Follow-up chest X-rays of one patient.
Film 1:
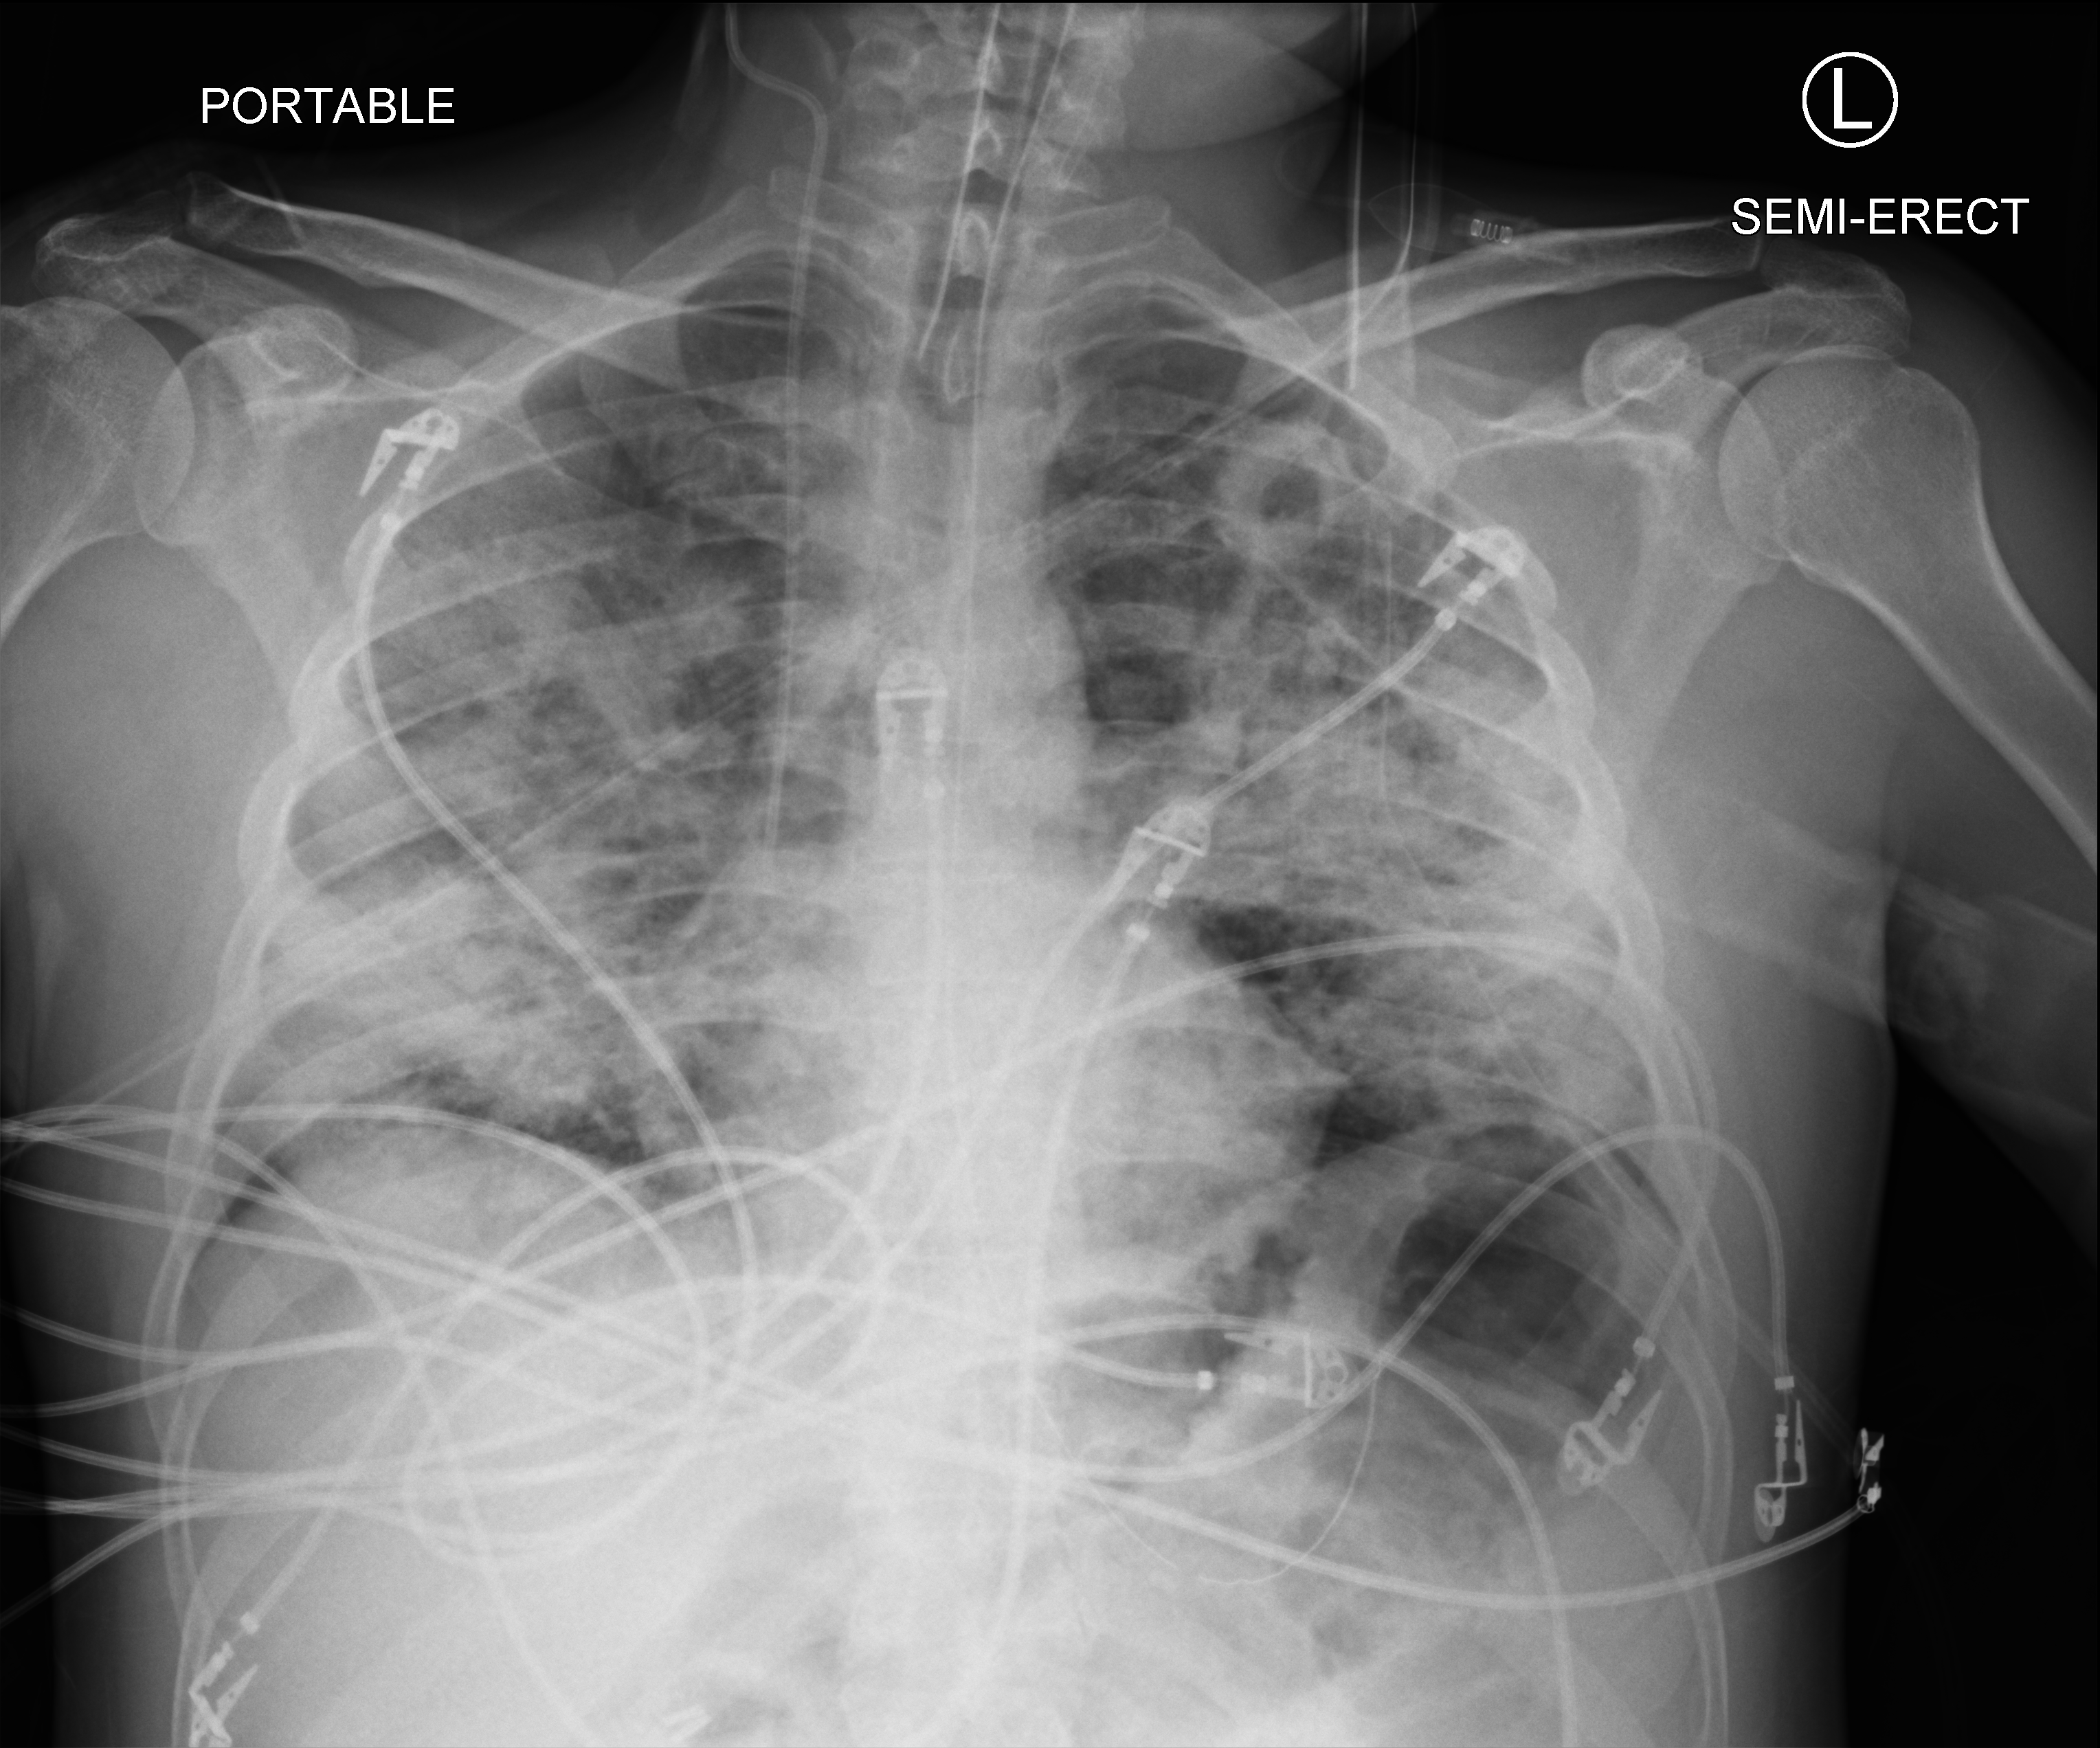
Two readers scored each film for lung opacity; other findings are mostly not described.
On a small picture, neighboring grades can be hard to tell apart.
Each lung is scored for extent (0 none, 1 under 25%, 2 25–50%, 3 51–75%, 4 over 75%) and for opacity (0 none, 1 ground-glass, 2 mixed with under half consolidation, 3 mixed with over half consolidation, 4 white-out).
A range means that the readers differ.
Right lung extent 3–4, opacity 3; left lung extent 3–4, opacity 3. Mean totals: extent 7 of 8, opacity 6 of 8.
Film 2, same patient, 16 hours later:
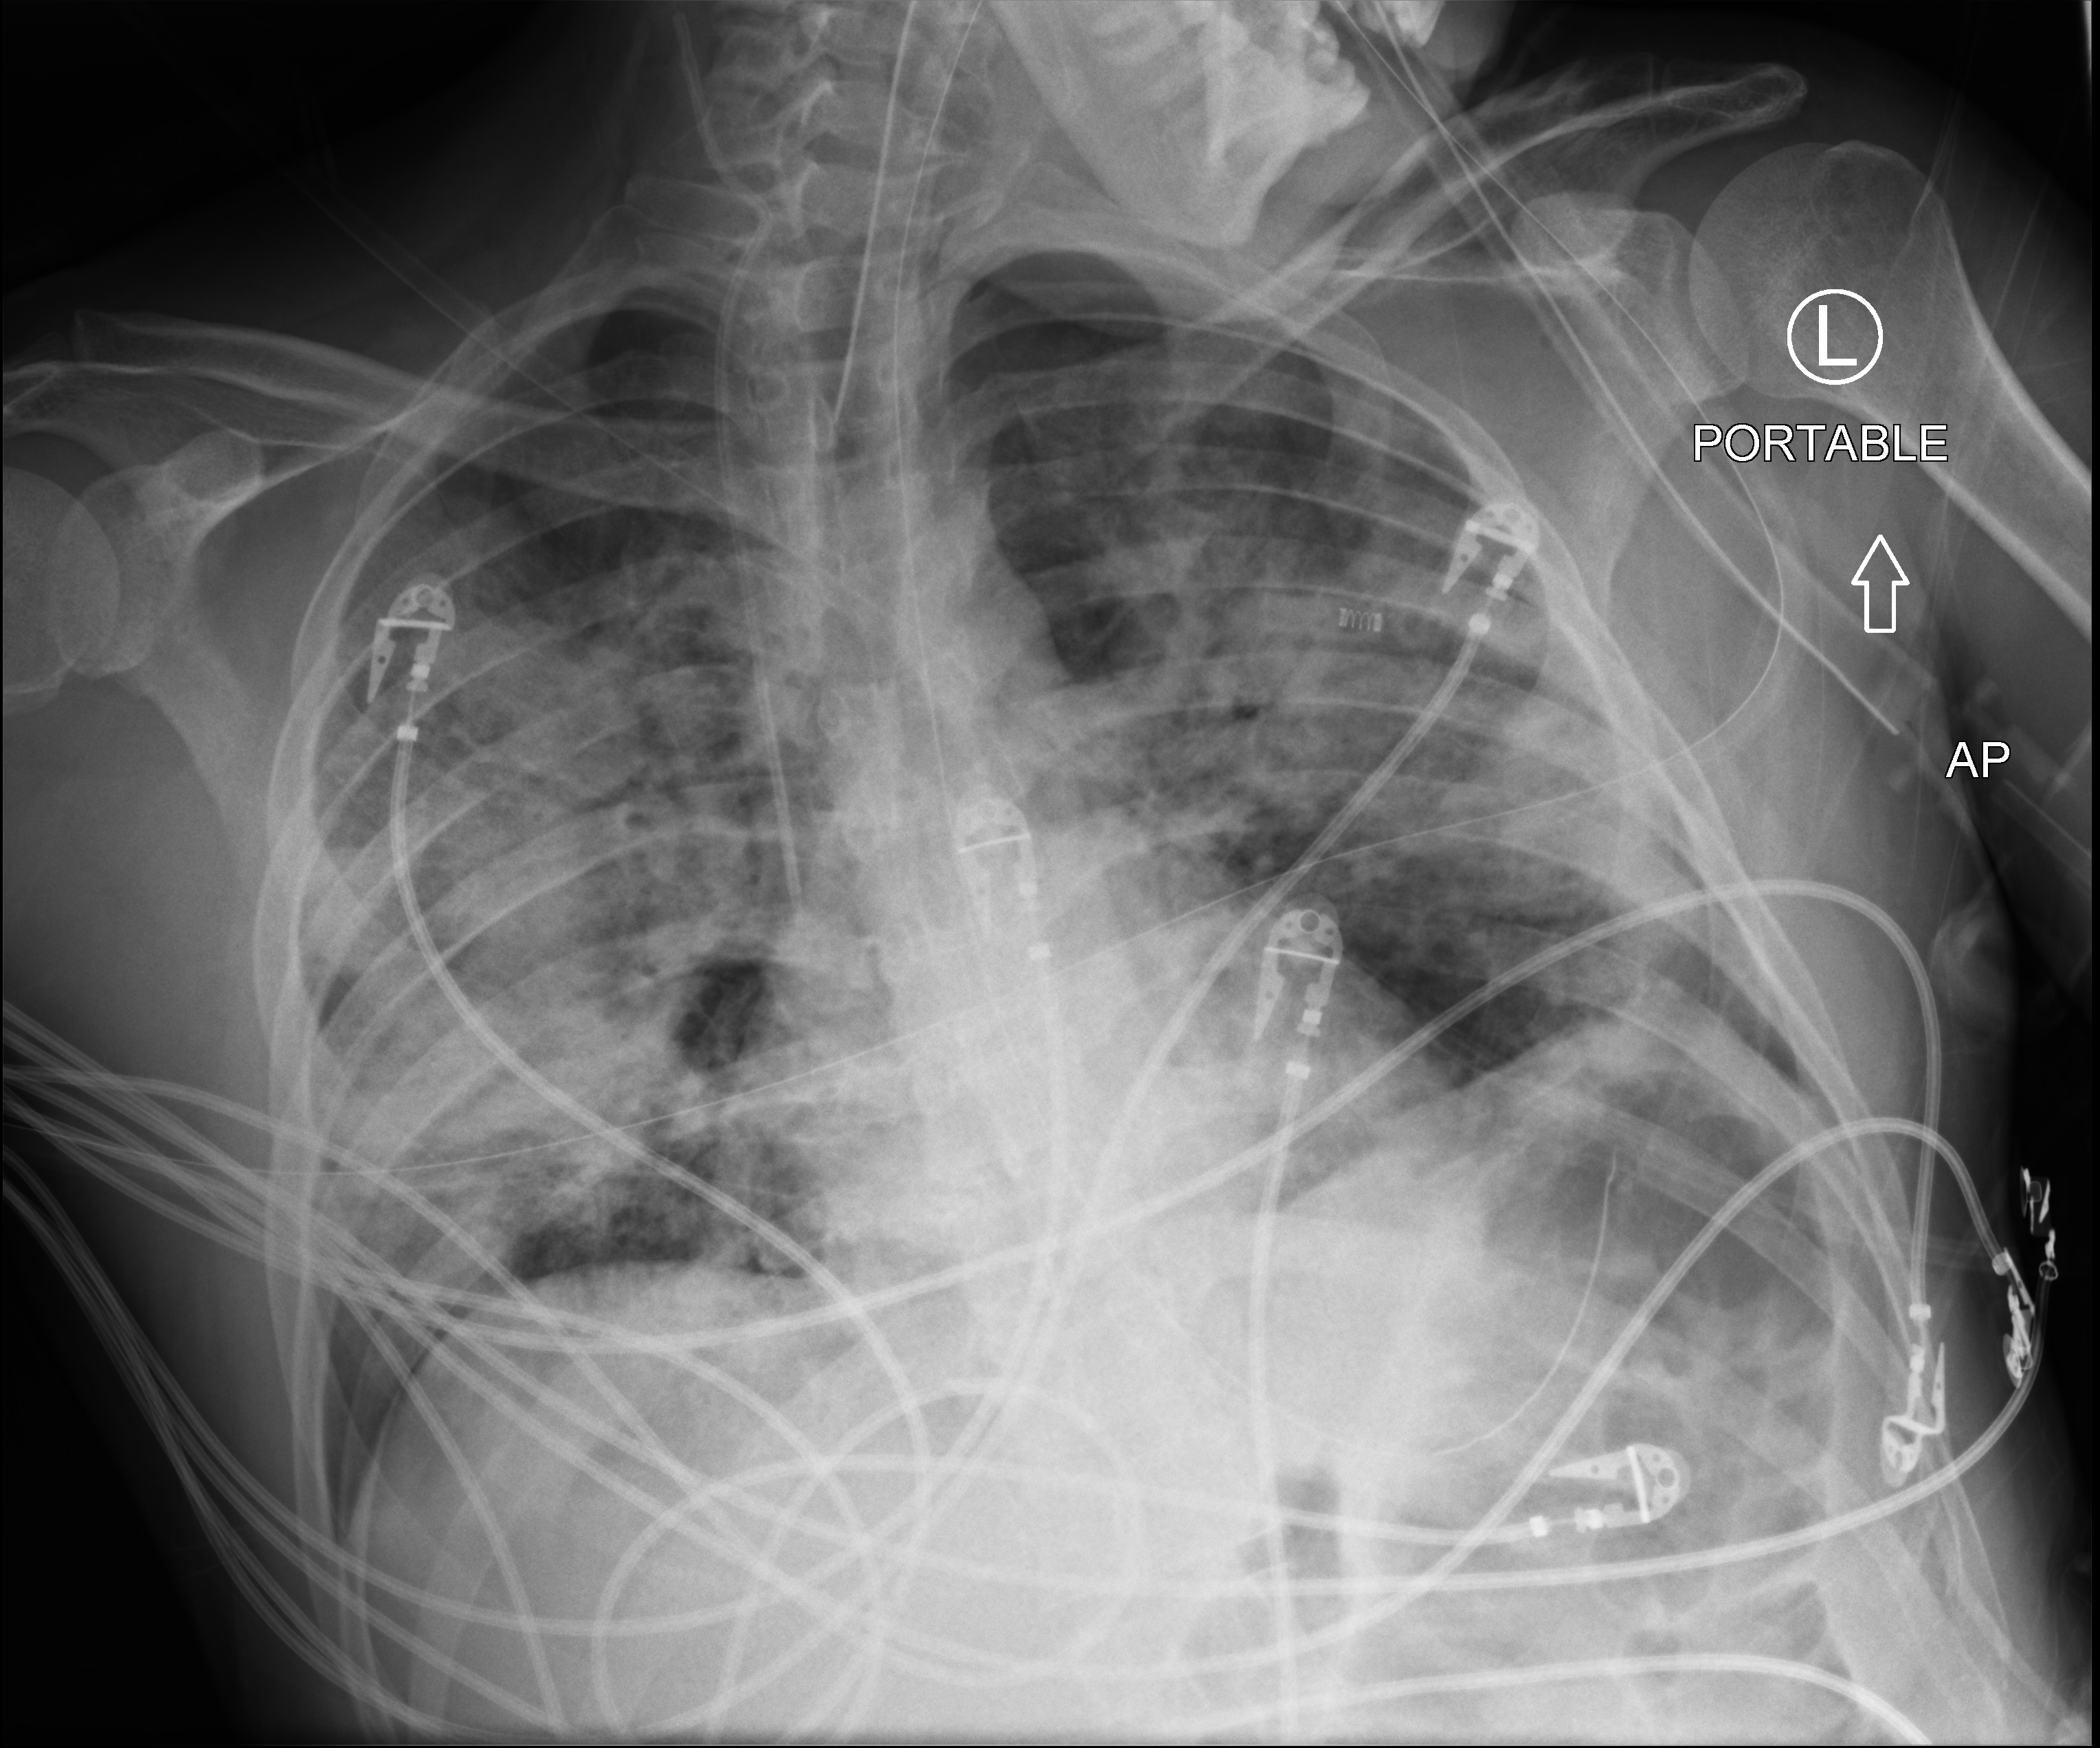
Right lung extent 4, opacity 3; left lung extent 4, opacity 3. Mean totals: extent 8 of 8, opacity 6 of 8.
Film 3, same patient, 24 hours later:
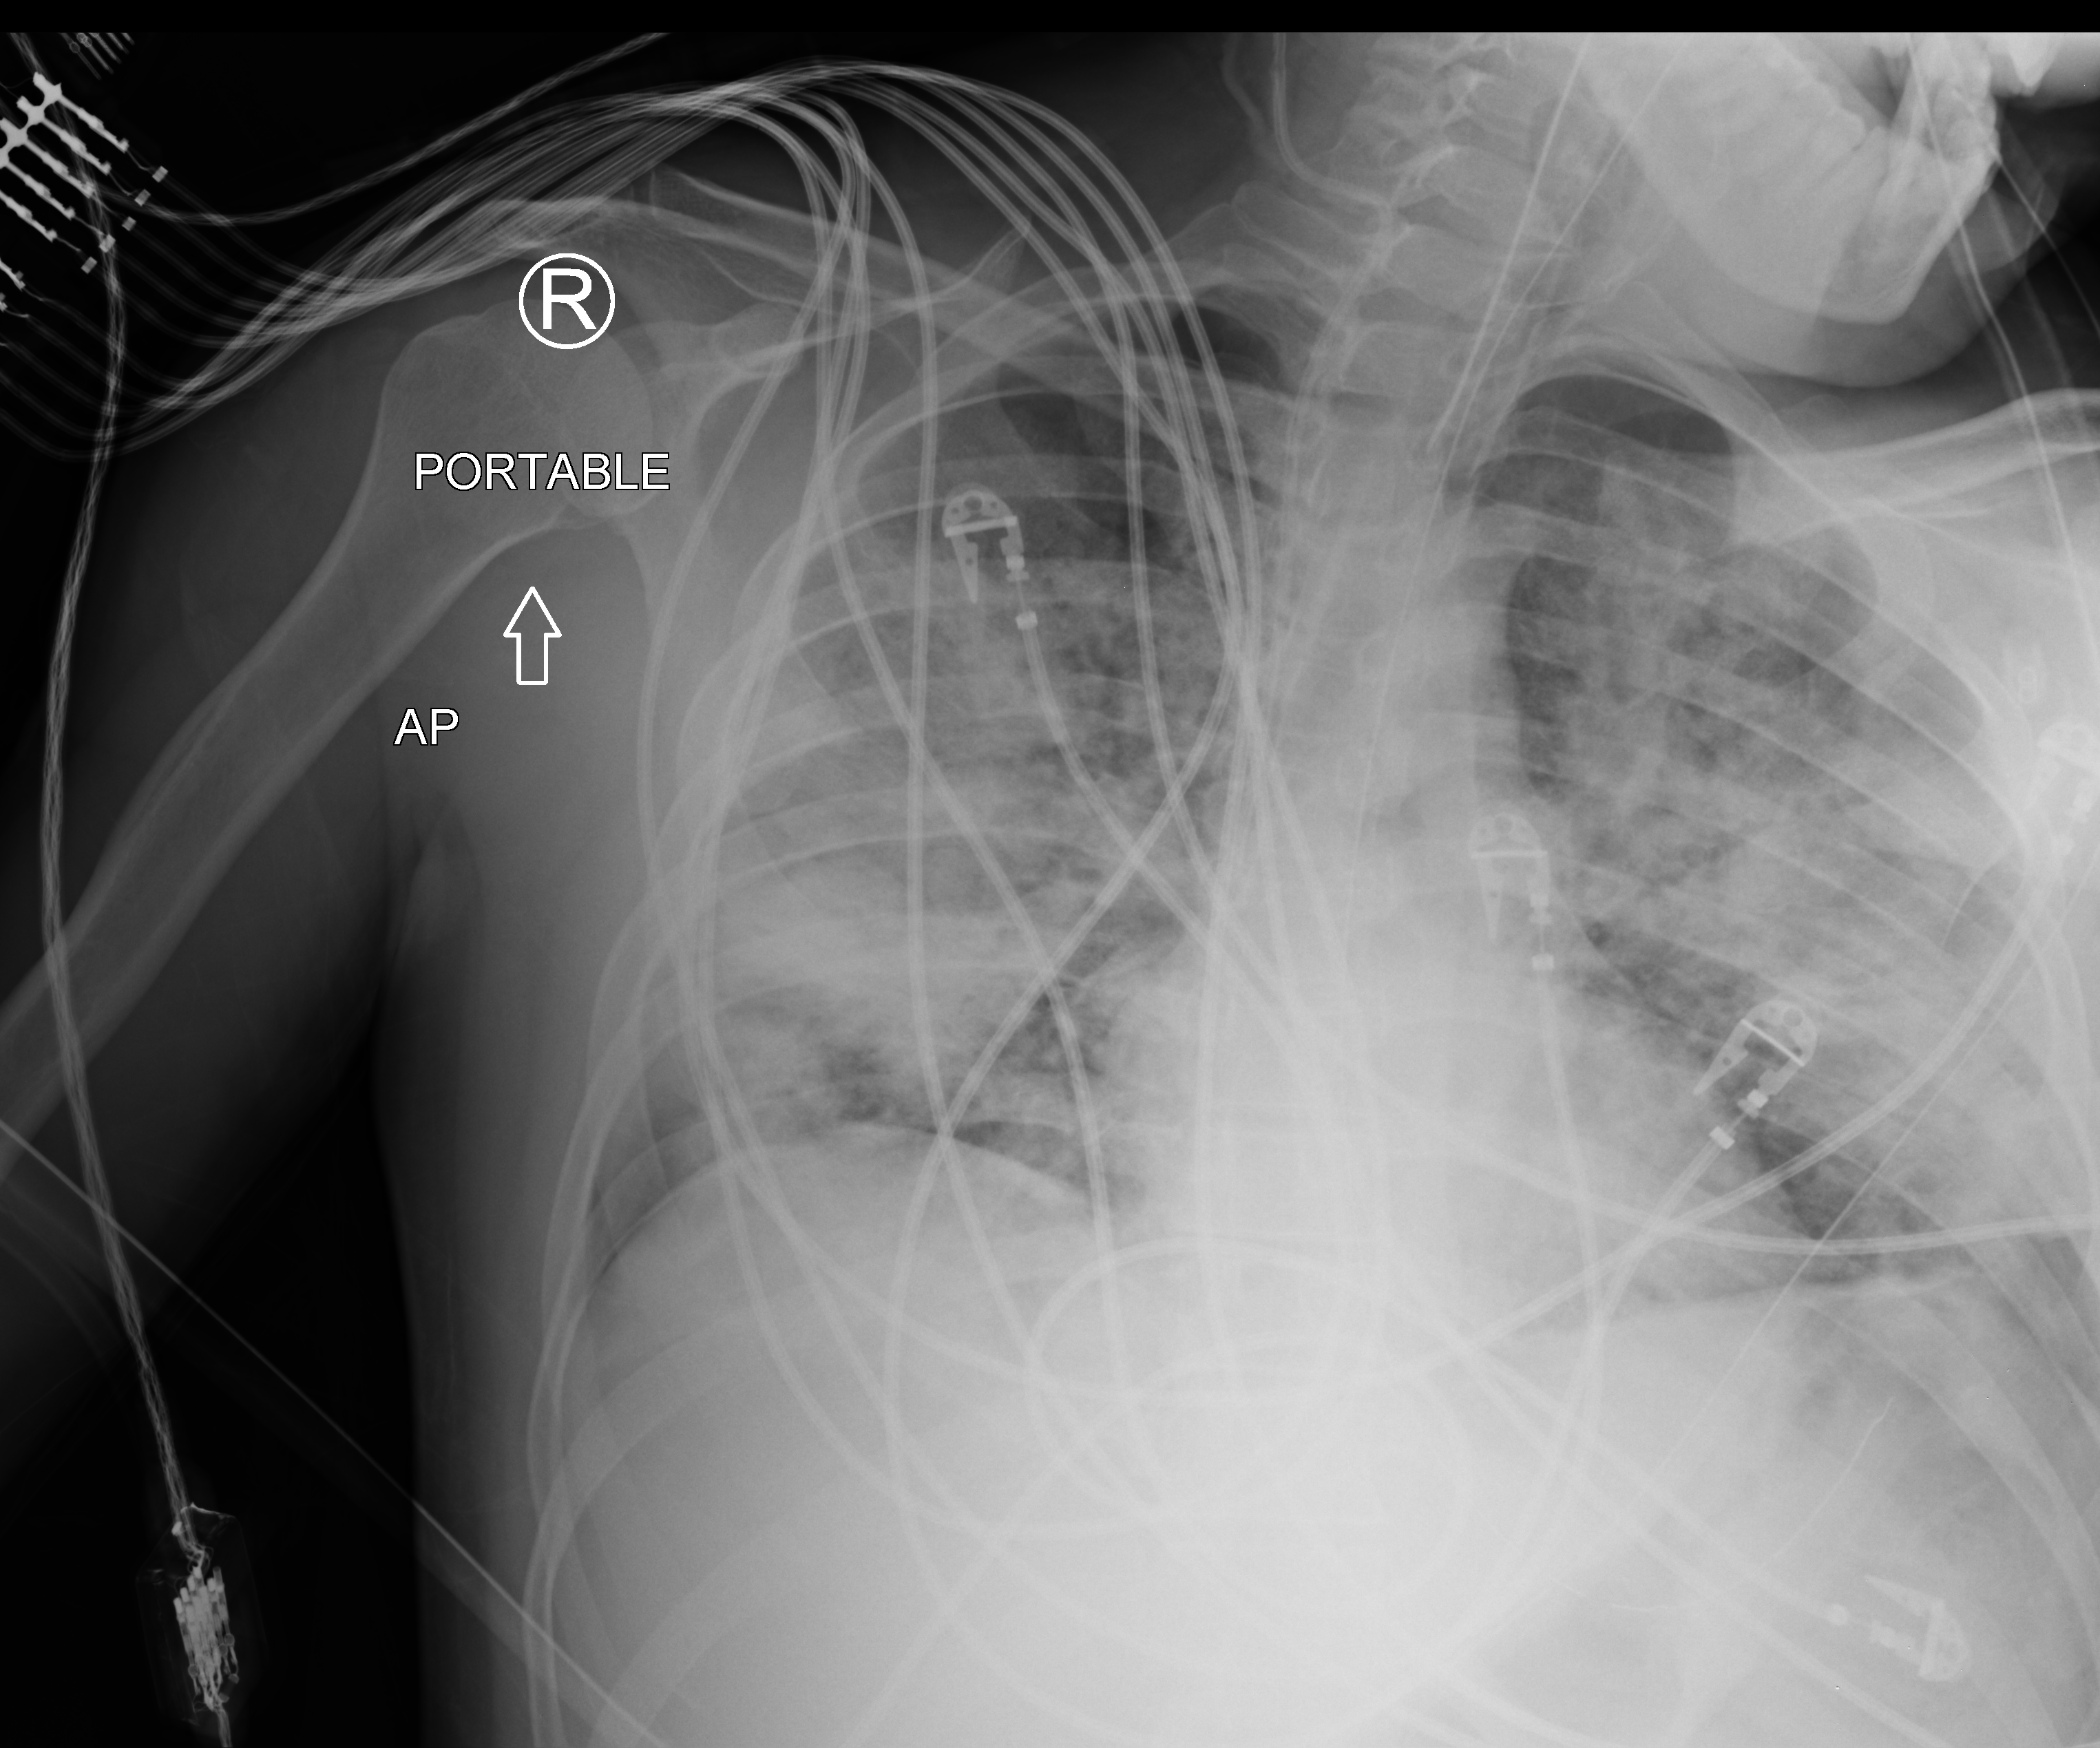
Right lung extent 4, opacity 3; left lung extent 4, opacity 3. Mean totals: extent 8 of 8, opacity 6 of 8.
Mean total extent rose from 7 of 8 on the first film to 8 on the last.